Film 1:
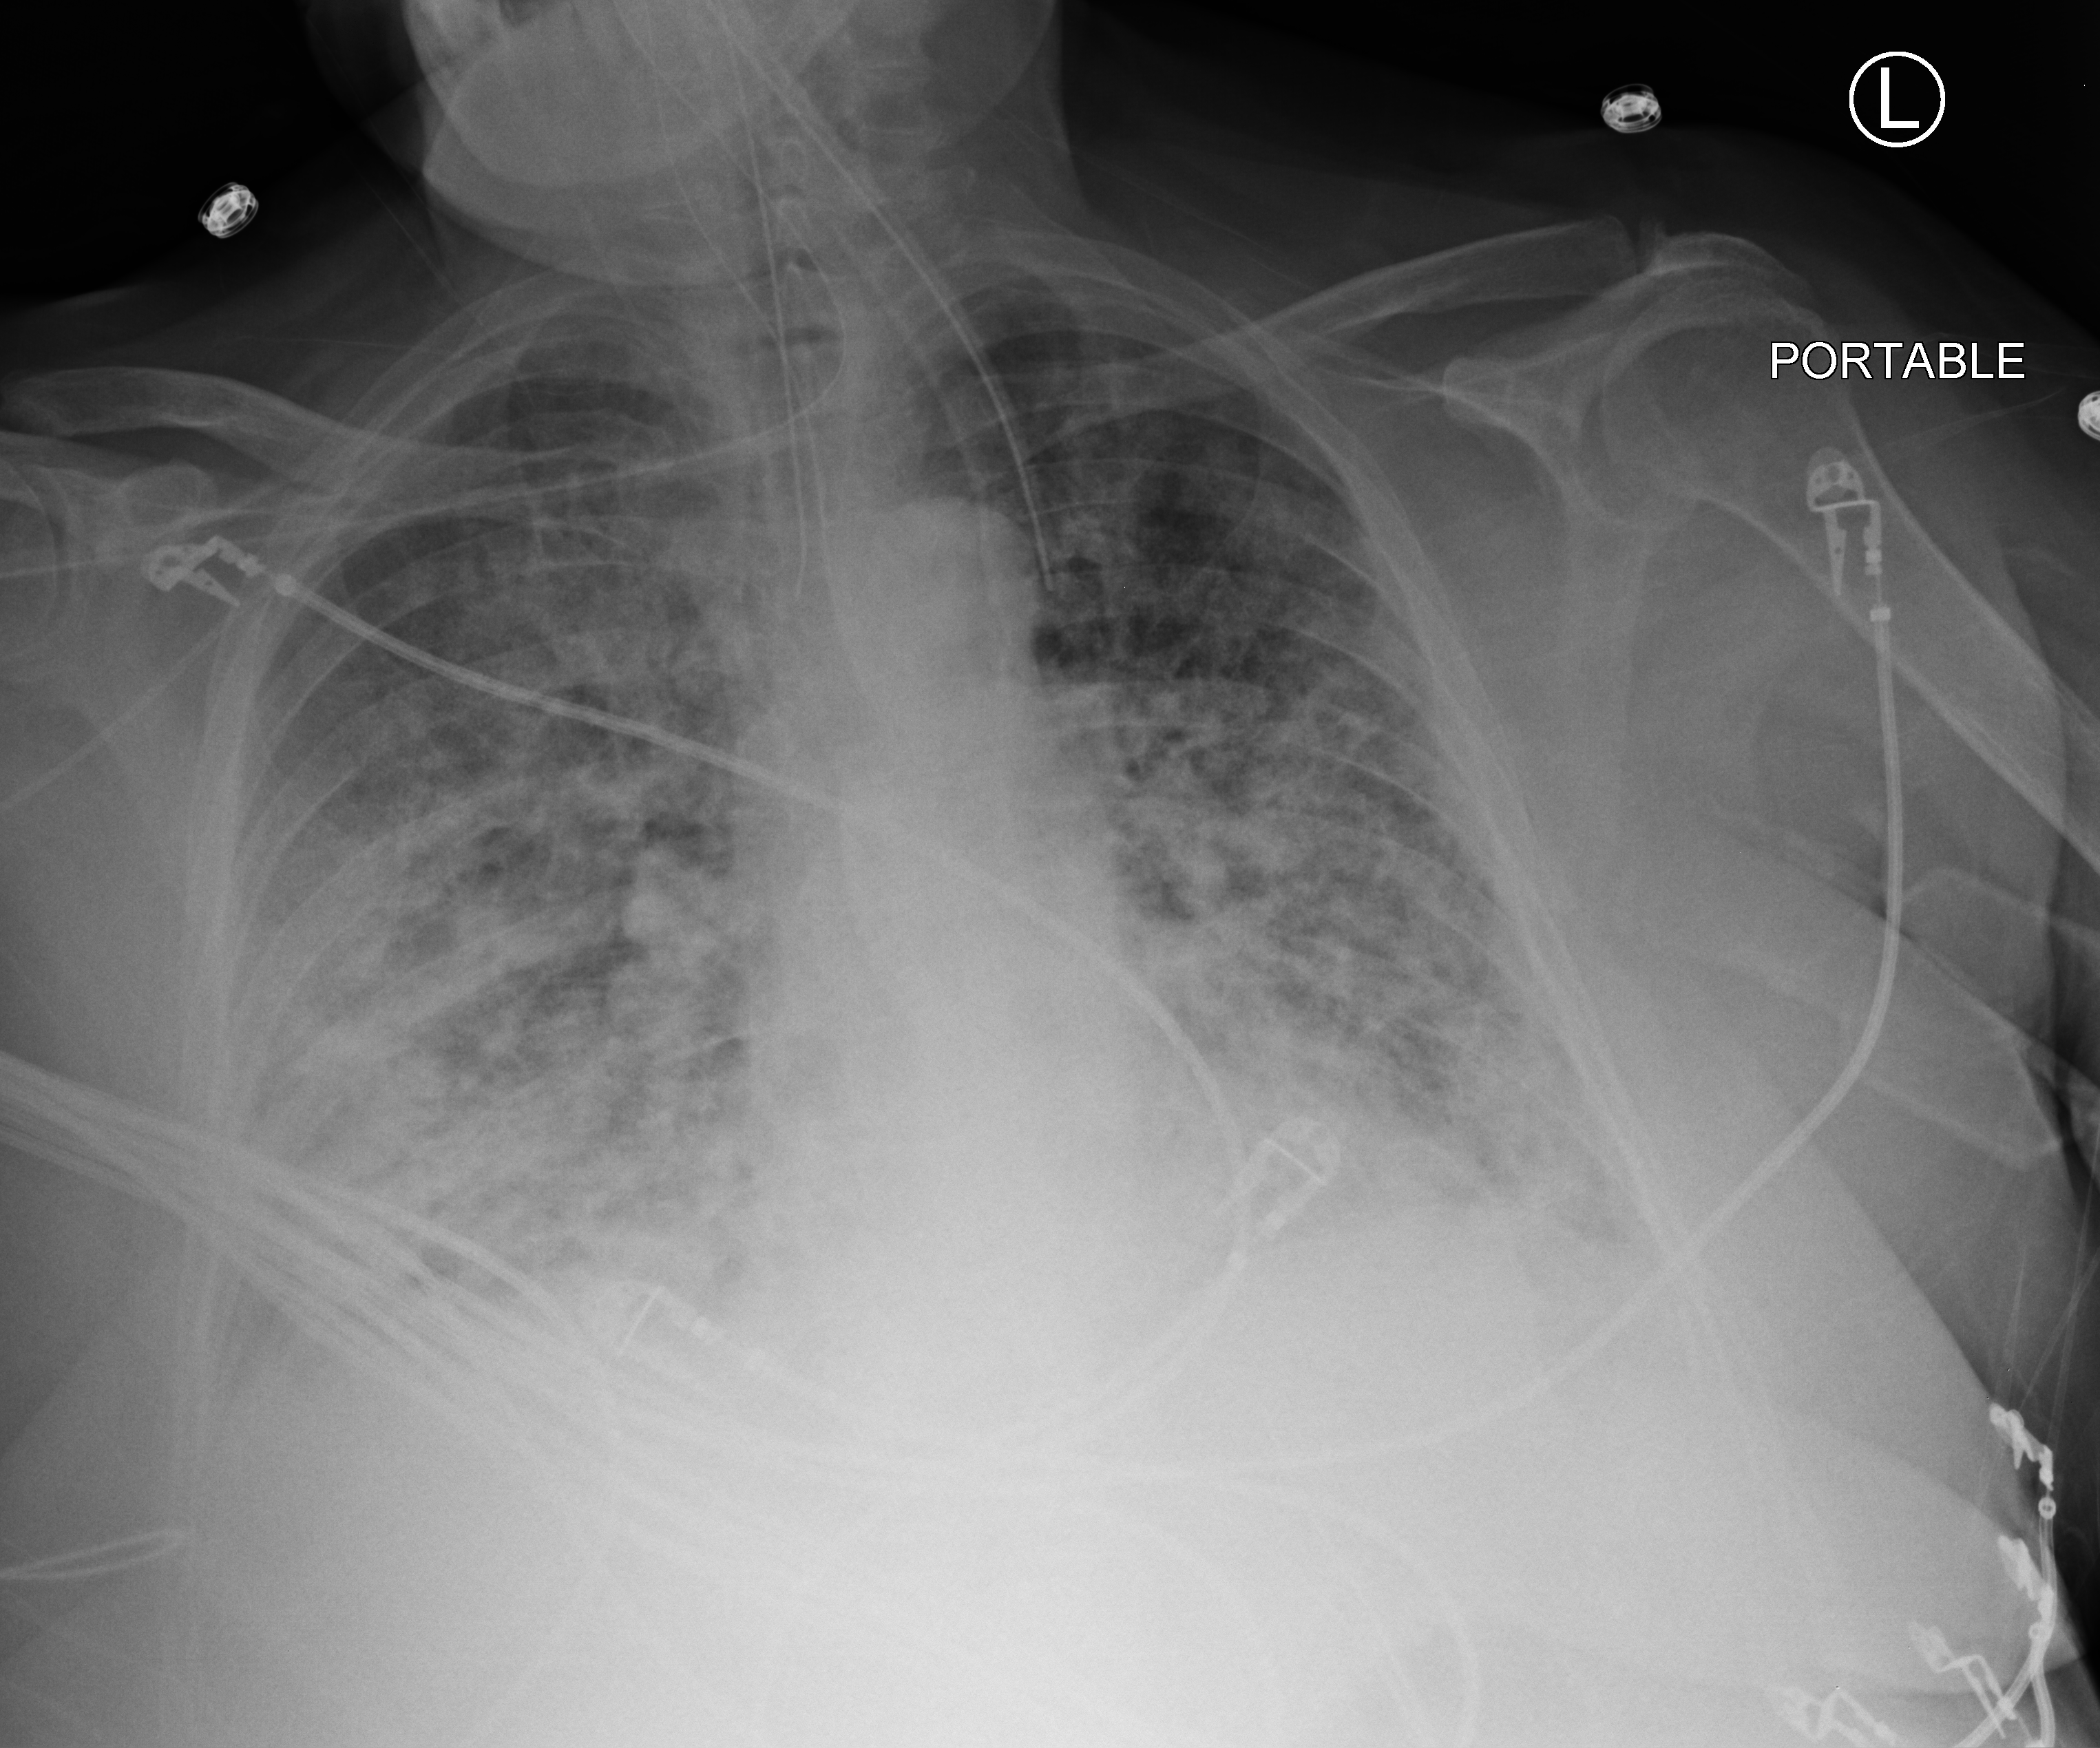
Chest X-ray, frontal view.
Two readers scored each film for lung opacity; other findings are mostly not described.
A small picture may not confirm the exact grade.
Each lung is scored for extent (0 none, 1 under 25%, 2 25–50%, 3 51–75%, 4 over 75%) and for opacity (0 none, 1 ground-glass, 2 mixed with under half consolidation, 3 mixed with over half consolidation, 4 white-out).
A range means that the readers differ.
Right lung extent 4, opacity 3; left lung extent 4, opacity 3. Mean totals: extent 8 of 8, opacity 6 of 8.
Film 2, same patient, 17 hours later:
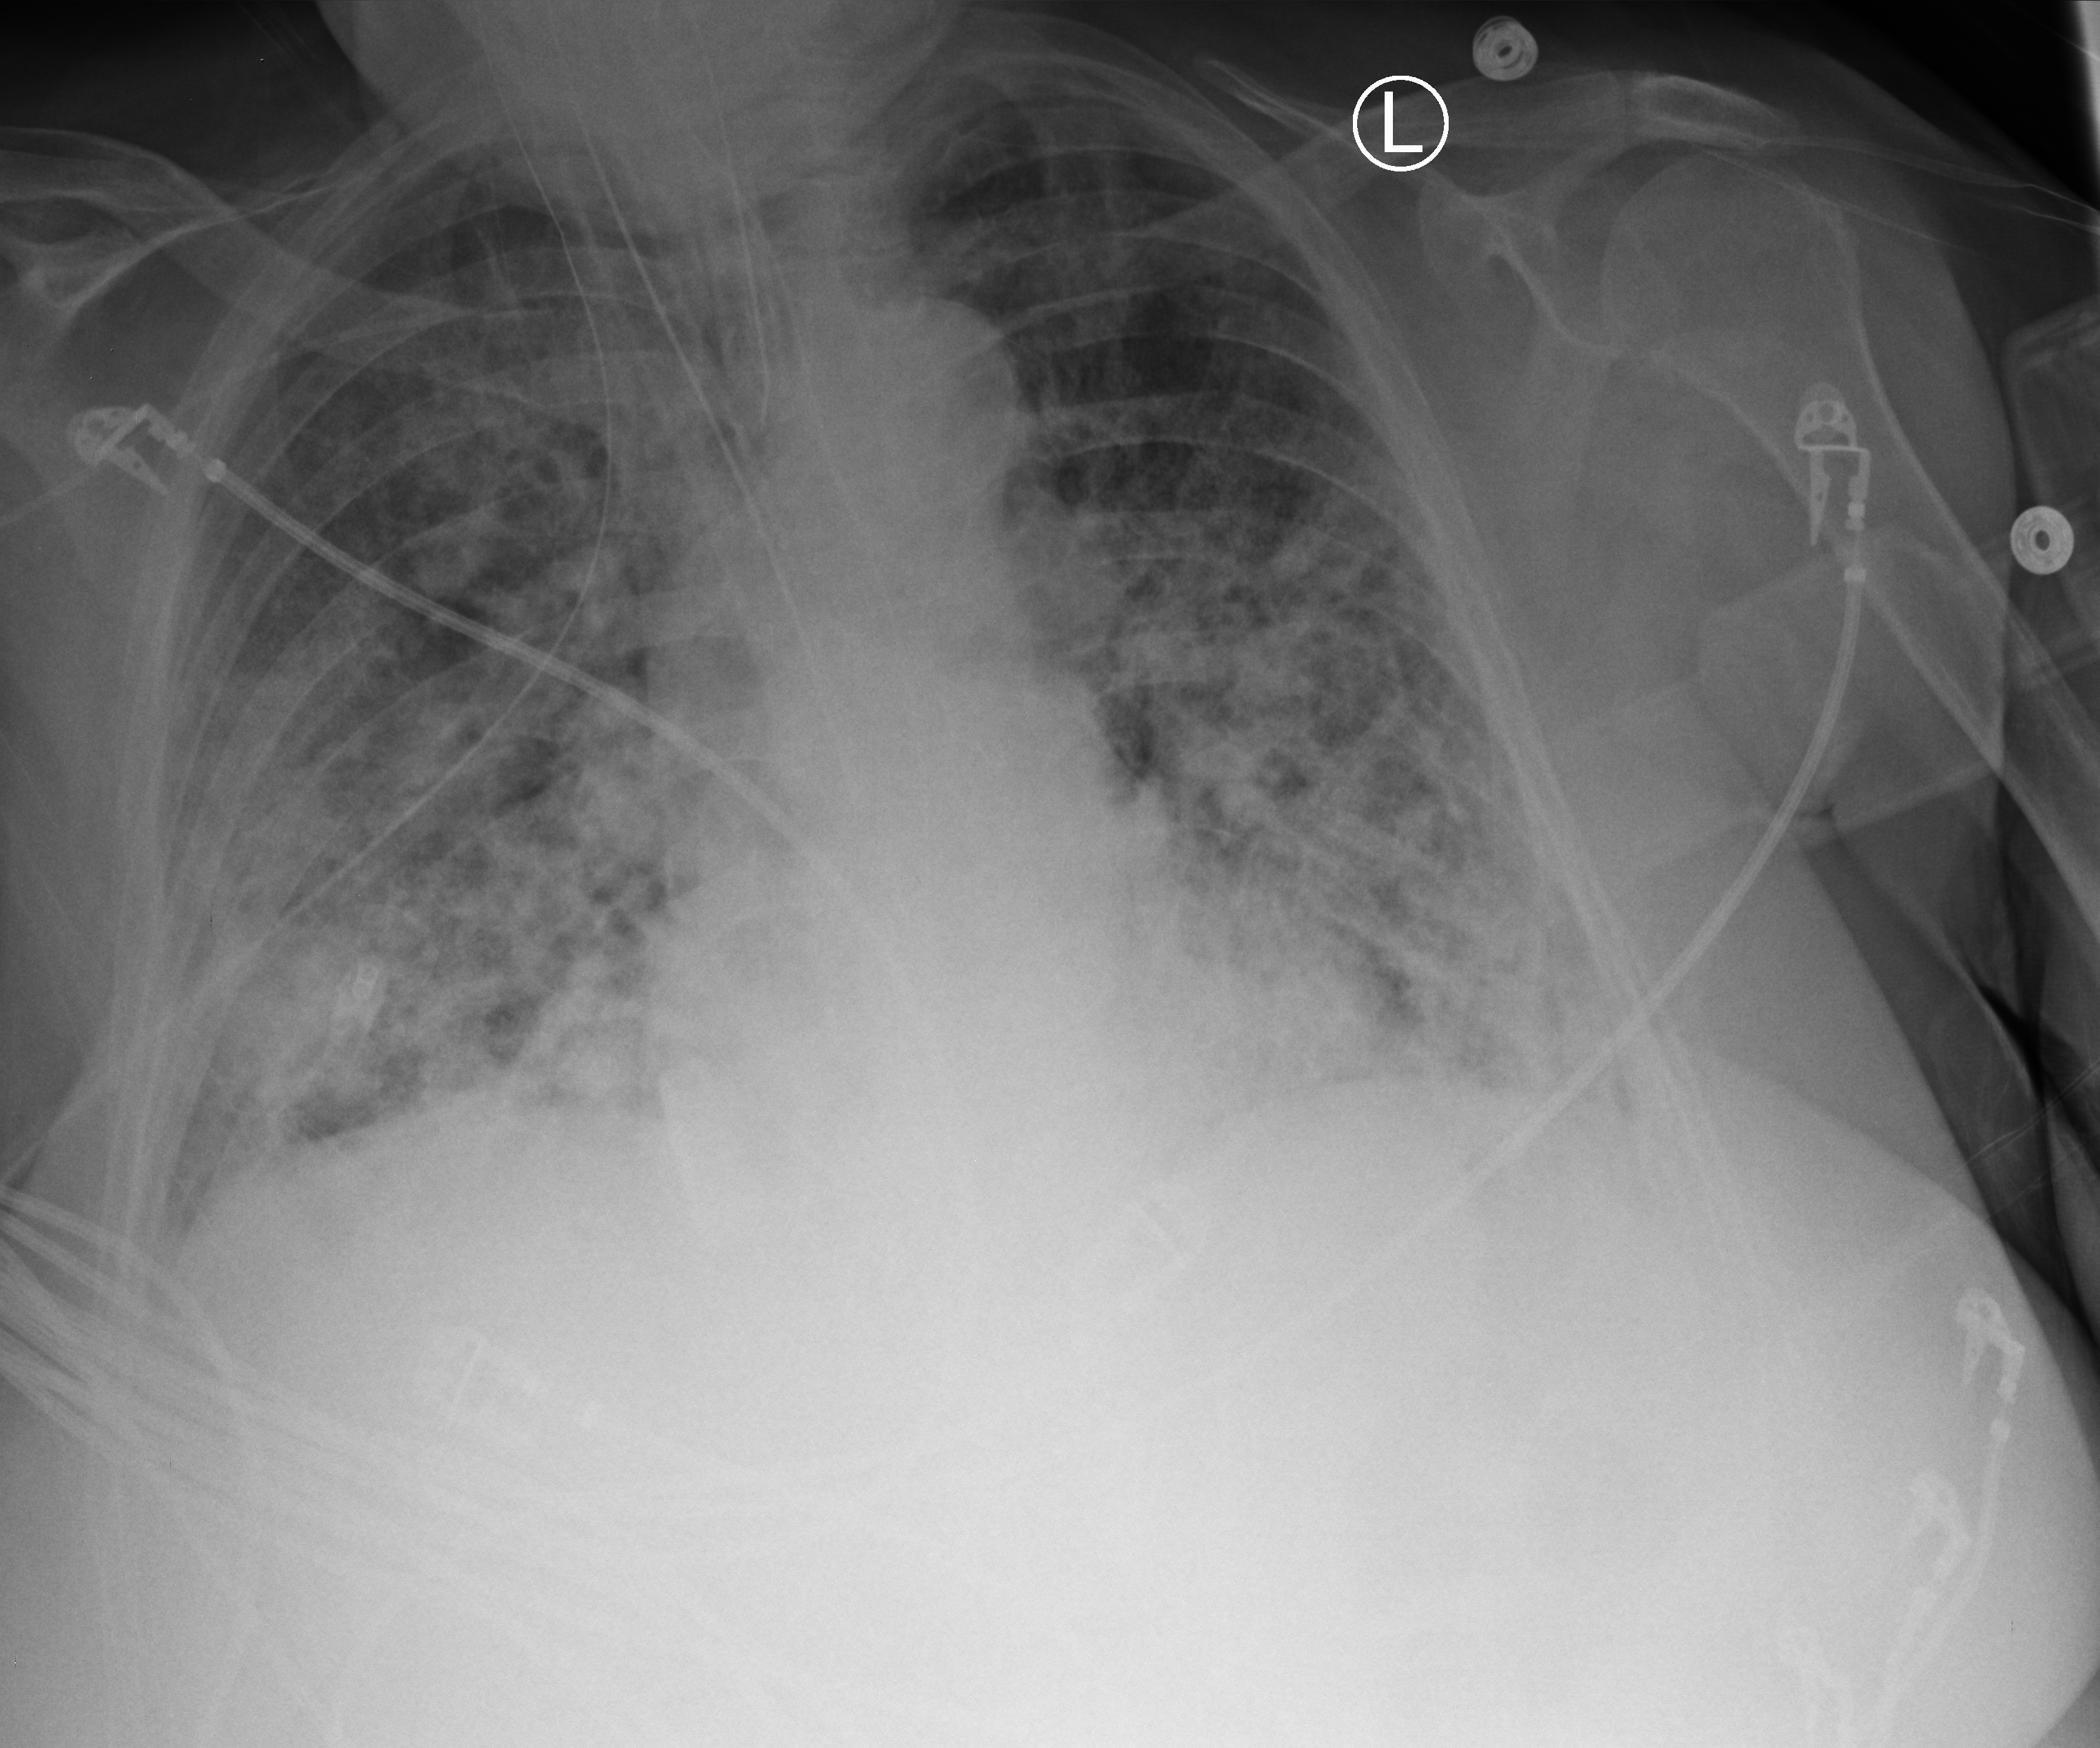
Right lung extent 4, opacity 3; left lung extent 3–4, opacity 3. Mean totals: extent 7.5 of 8, opacity 6 of 8.
From the first film to the last, mean total extent fell from 8 to 7.5 of 8.